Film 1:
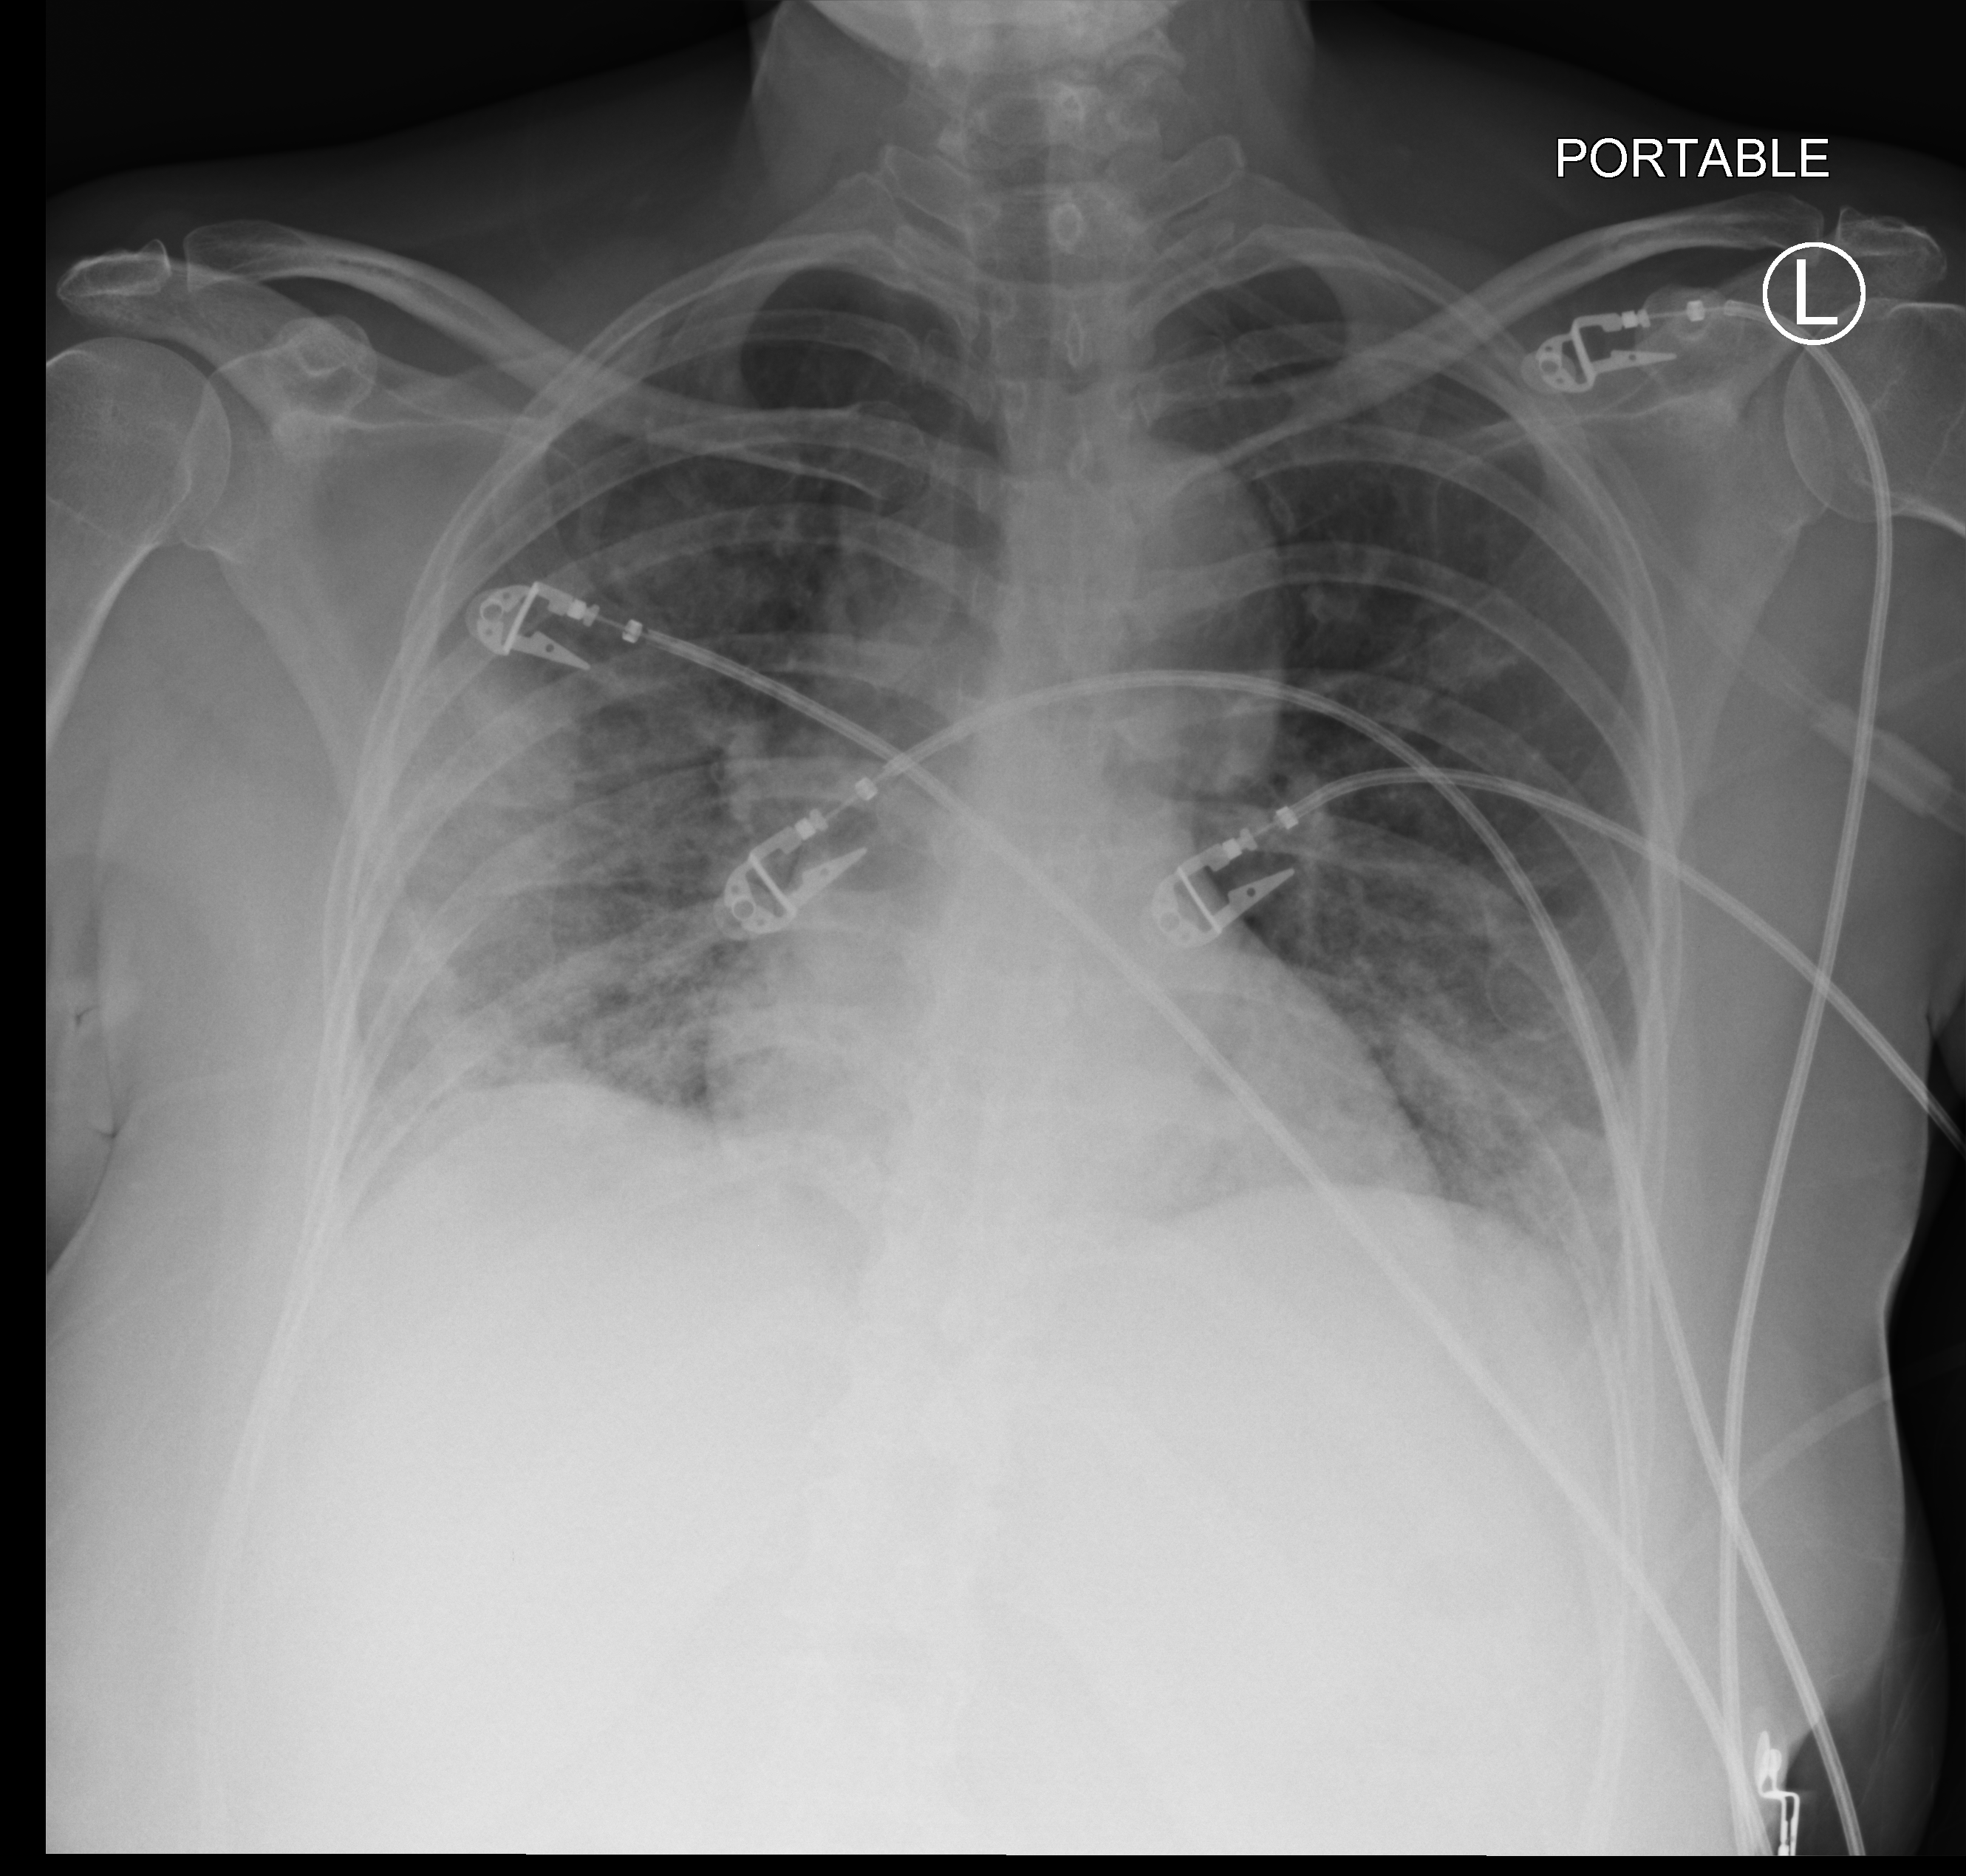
Frontal chest film.
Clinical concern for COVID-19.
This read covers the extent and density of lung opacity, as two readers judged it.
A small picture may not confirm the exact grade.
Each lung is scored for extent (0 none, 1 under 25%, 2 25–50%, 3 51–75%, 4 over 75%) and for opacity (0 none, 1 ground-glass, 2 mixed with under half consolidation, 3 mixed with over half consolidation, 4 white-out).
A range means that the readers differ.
Right lung extent 3, opacity 2; left lung extent 2, opacity 2. Mean totals: extent 5 of 8, opacity 4 of 8.
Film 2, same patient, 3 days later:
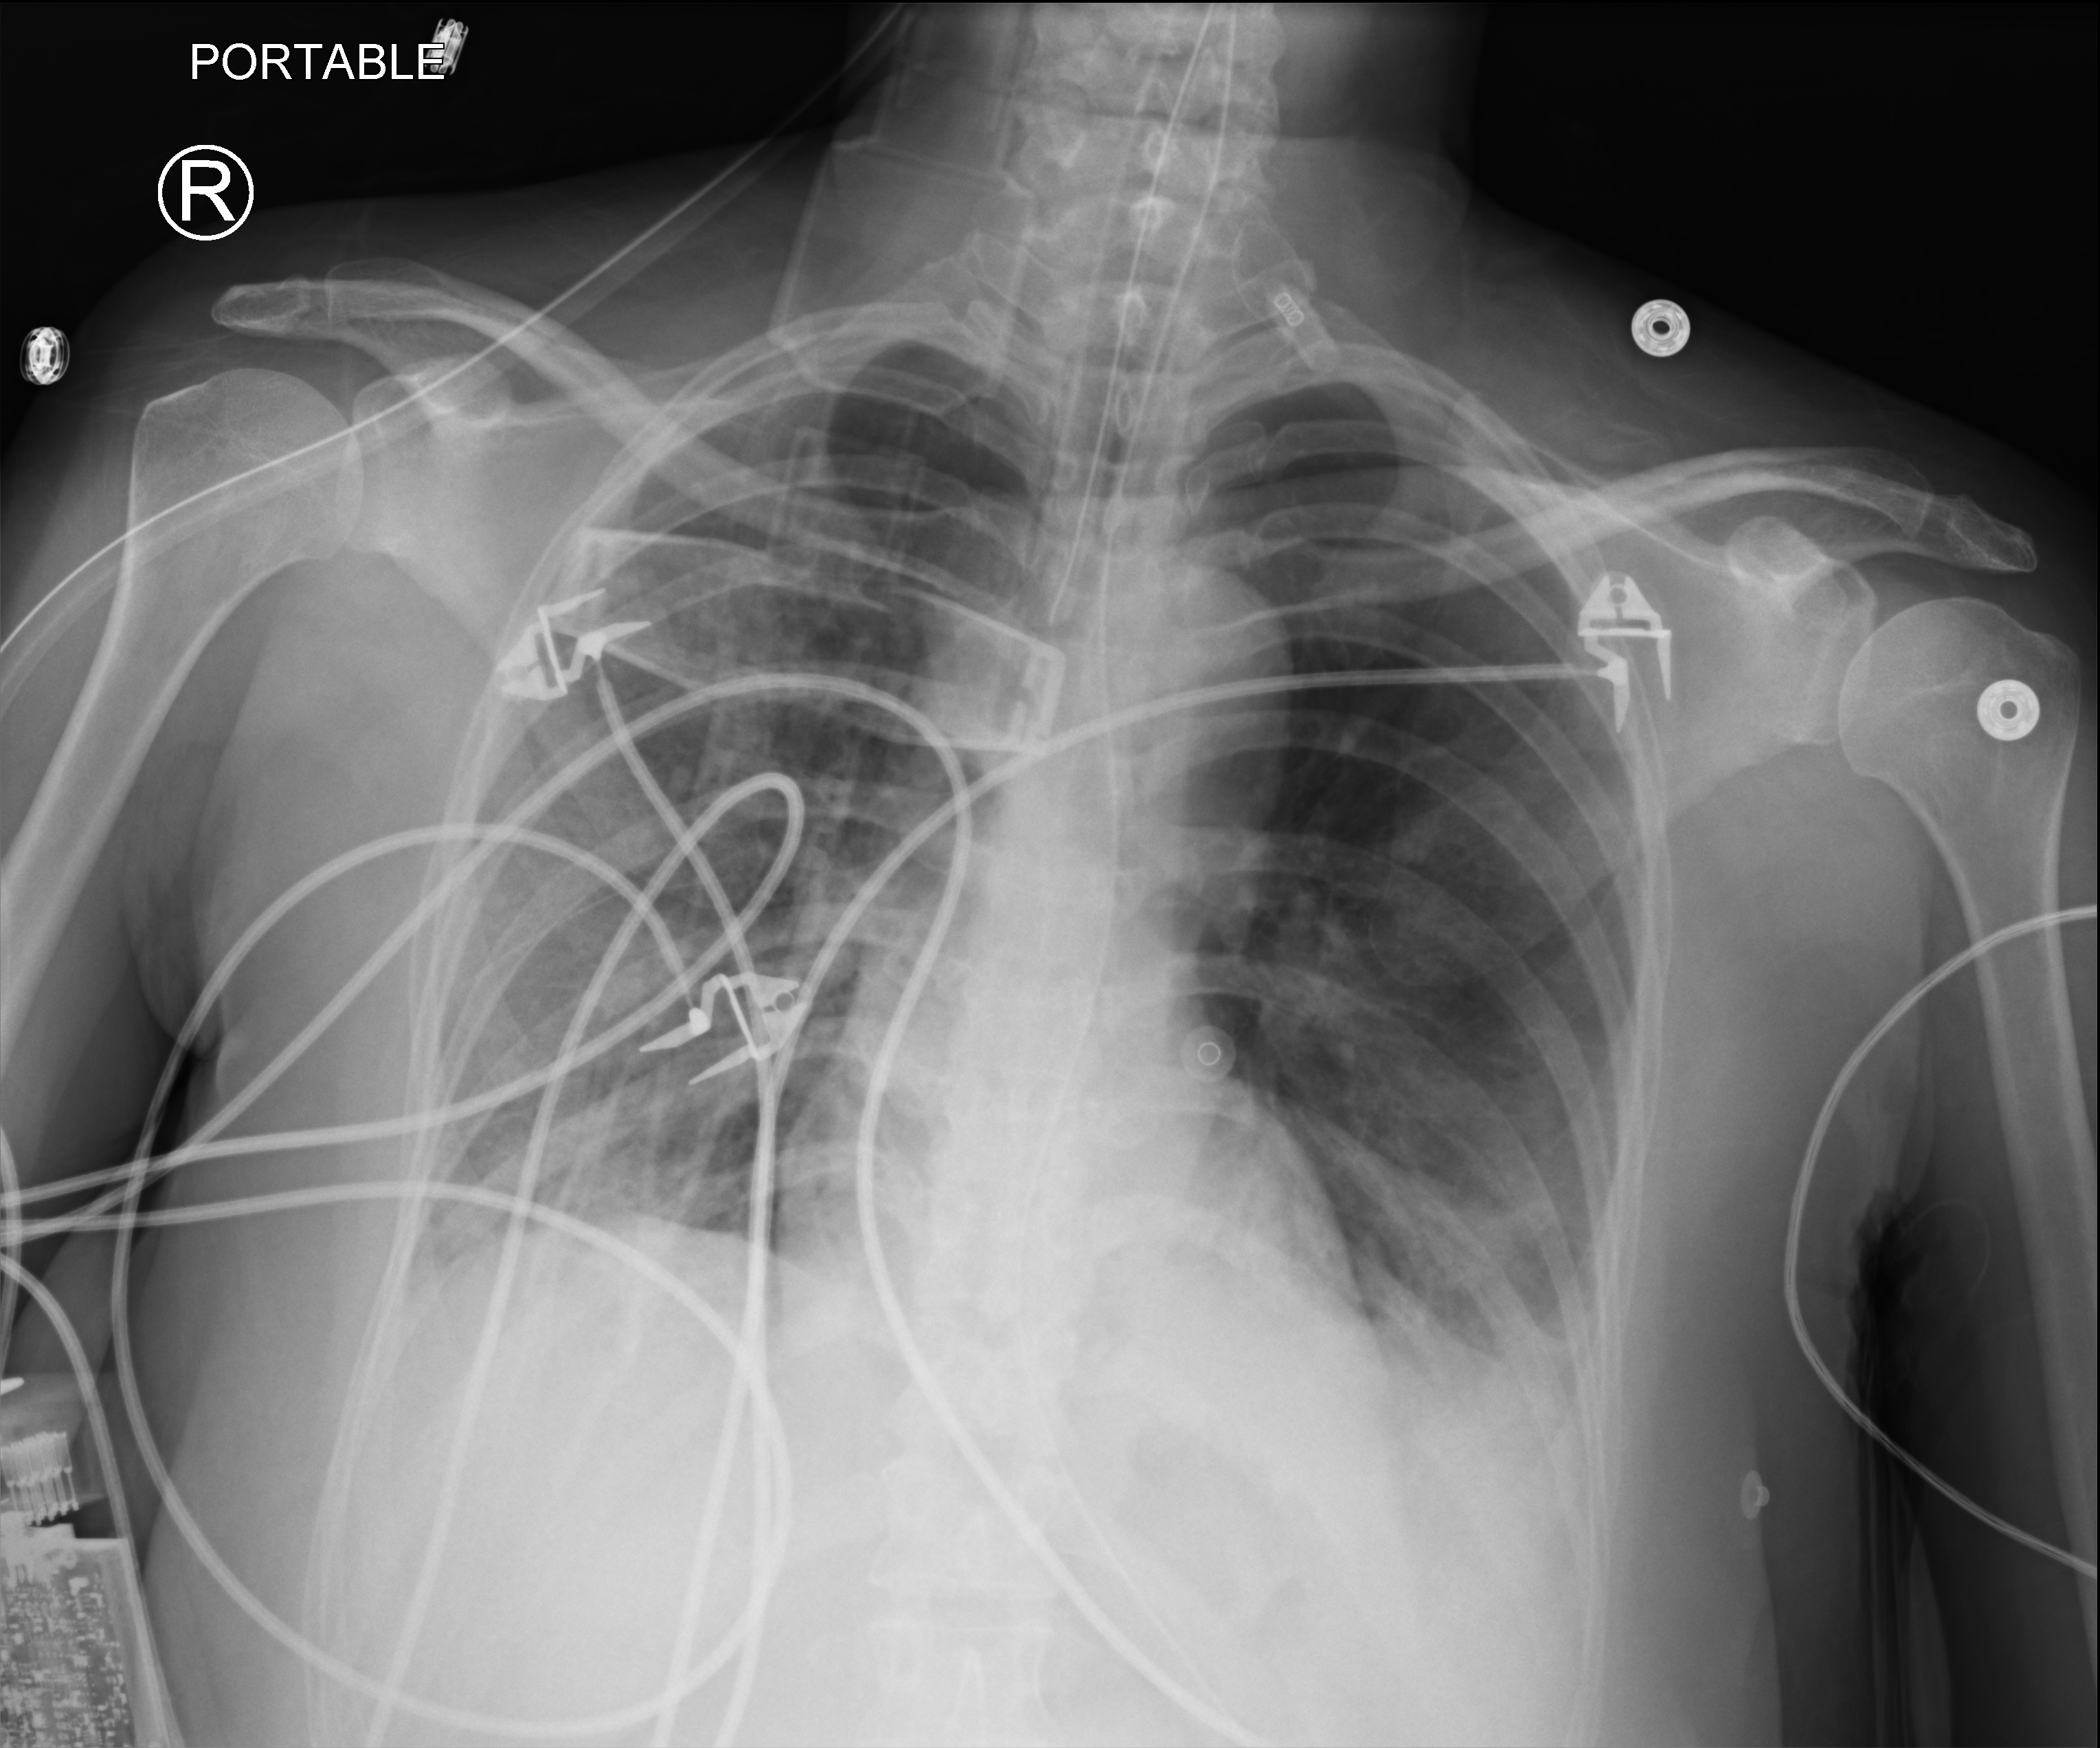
Right lung extent 3, opacity 1; left lung extent 1–2, opacity 1–2. Mean totals: extent 4.5 of 8, opacity 2.5 of 8.
Mean total extent fell from 5 of 8 on the first film to 4.5 on the last.